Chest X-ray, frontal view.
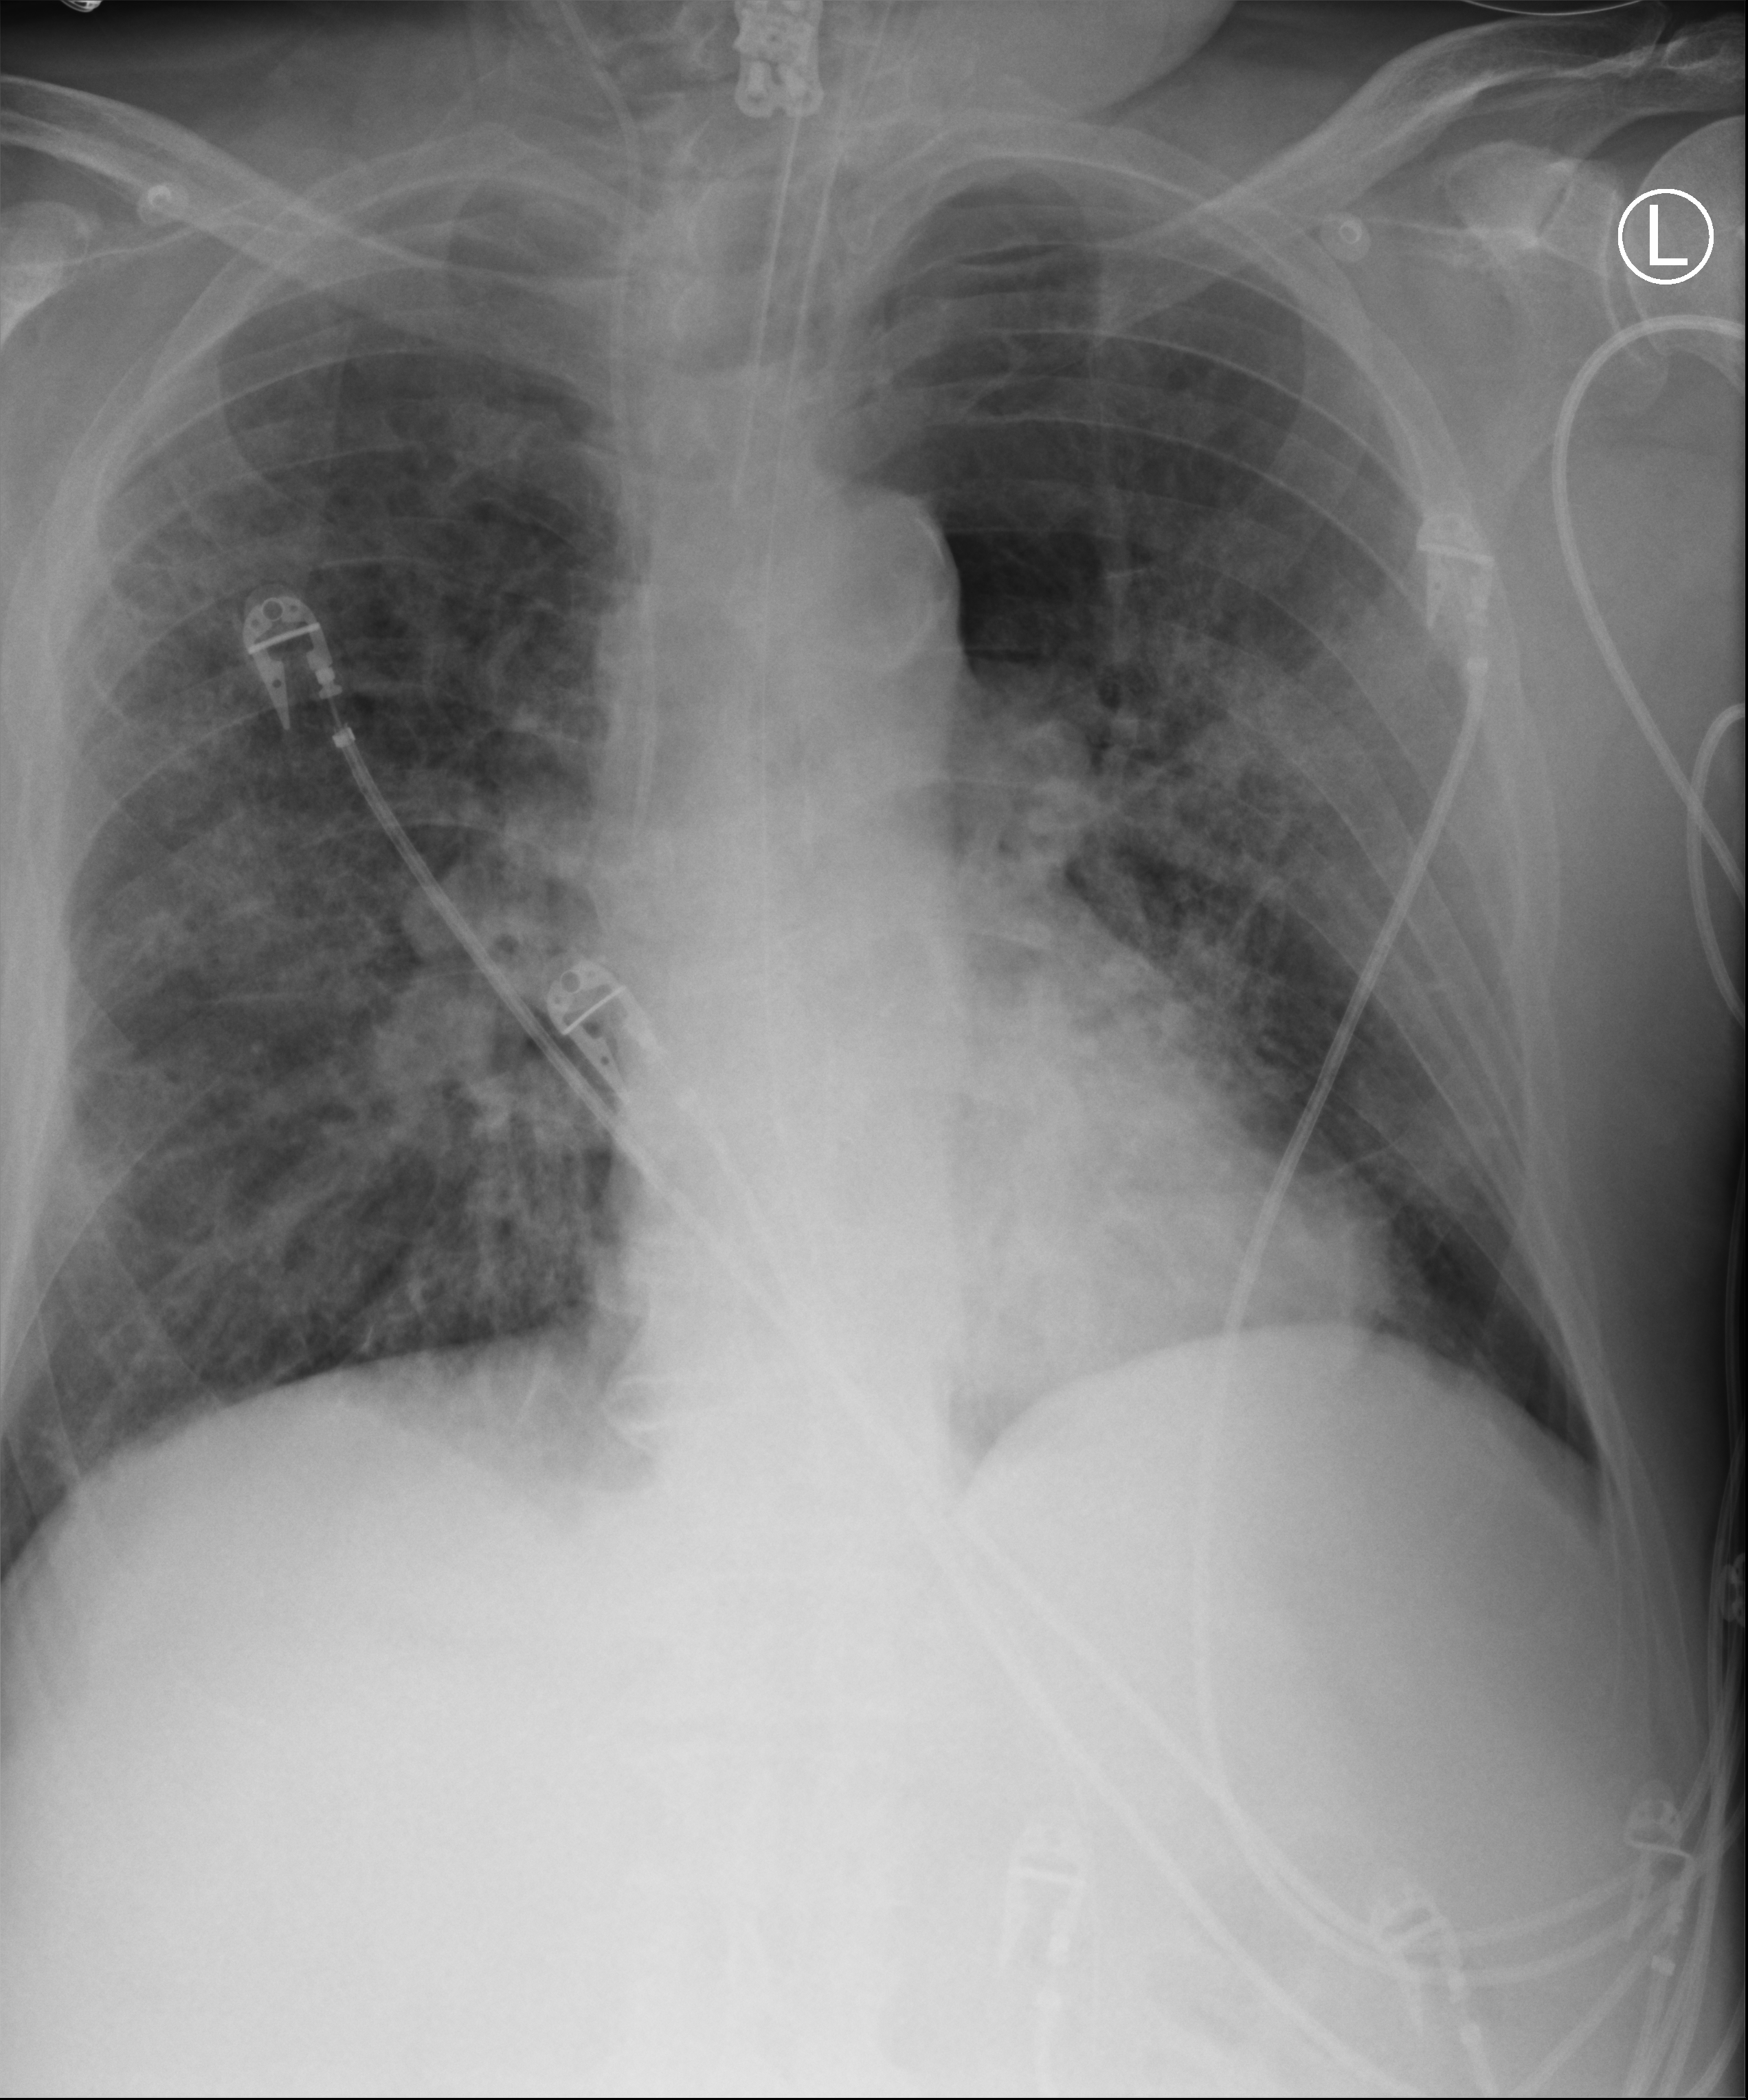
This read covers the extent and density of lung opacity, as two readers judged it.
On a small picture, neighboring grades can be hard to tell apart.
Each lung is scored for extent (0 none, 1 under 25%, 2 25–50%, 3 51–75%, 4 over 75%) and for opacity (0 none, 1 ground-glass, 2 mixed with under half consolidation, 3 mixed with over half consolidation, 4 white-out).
Reader 1: extent right 3, left 2 (total 5); opacity right 1, left 1 (total 2).
Reader 2: extent right 3, left 3 (total 6); opacity right 1, left 1 (total 2).